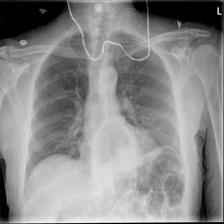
Frontal chest radiograph.
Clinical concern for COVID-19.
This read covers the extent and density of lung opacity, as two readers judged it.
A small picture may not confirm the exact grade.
Both lungs are clear of ground-glass opacity and consolidation.